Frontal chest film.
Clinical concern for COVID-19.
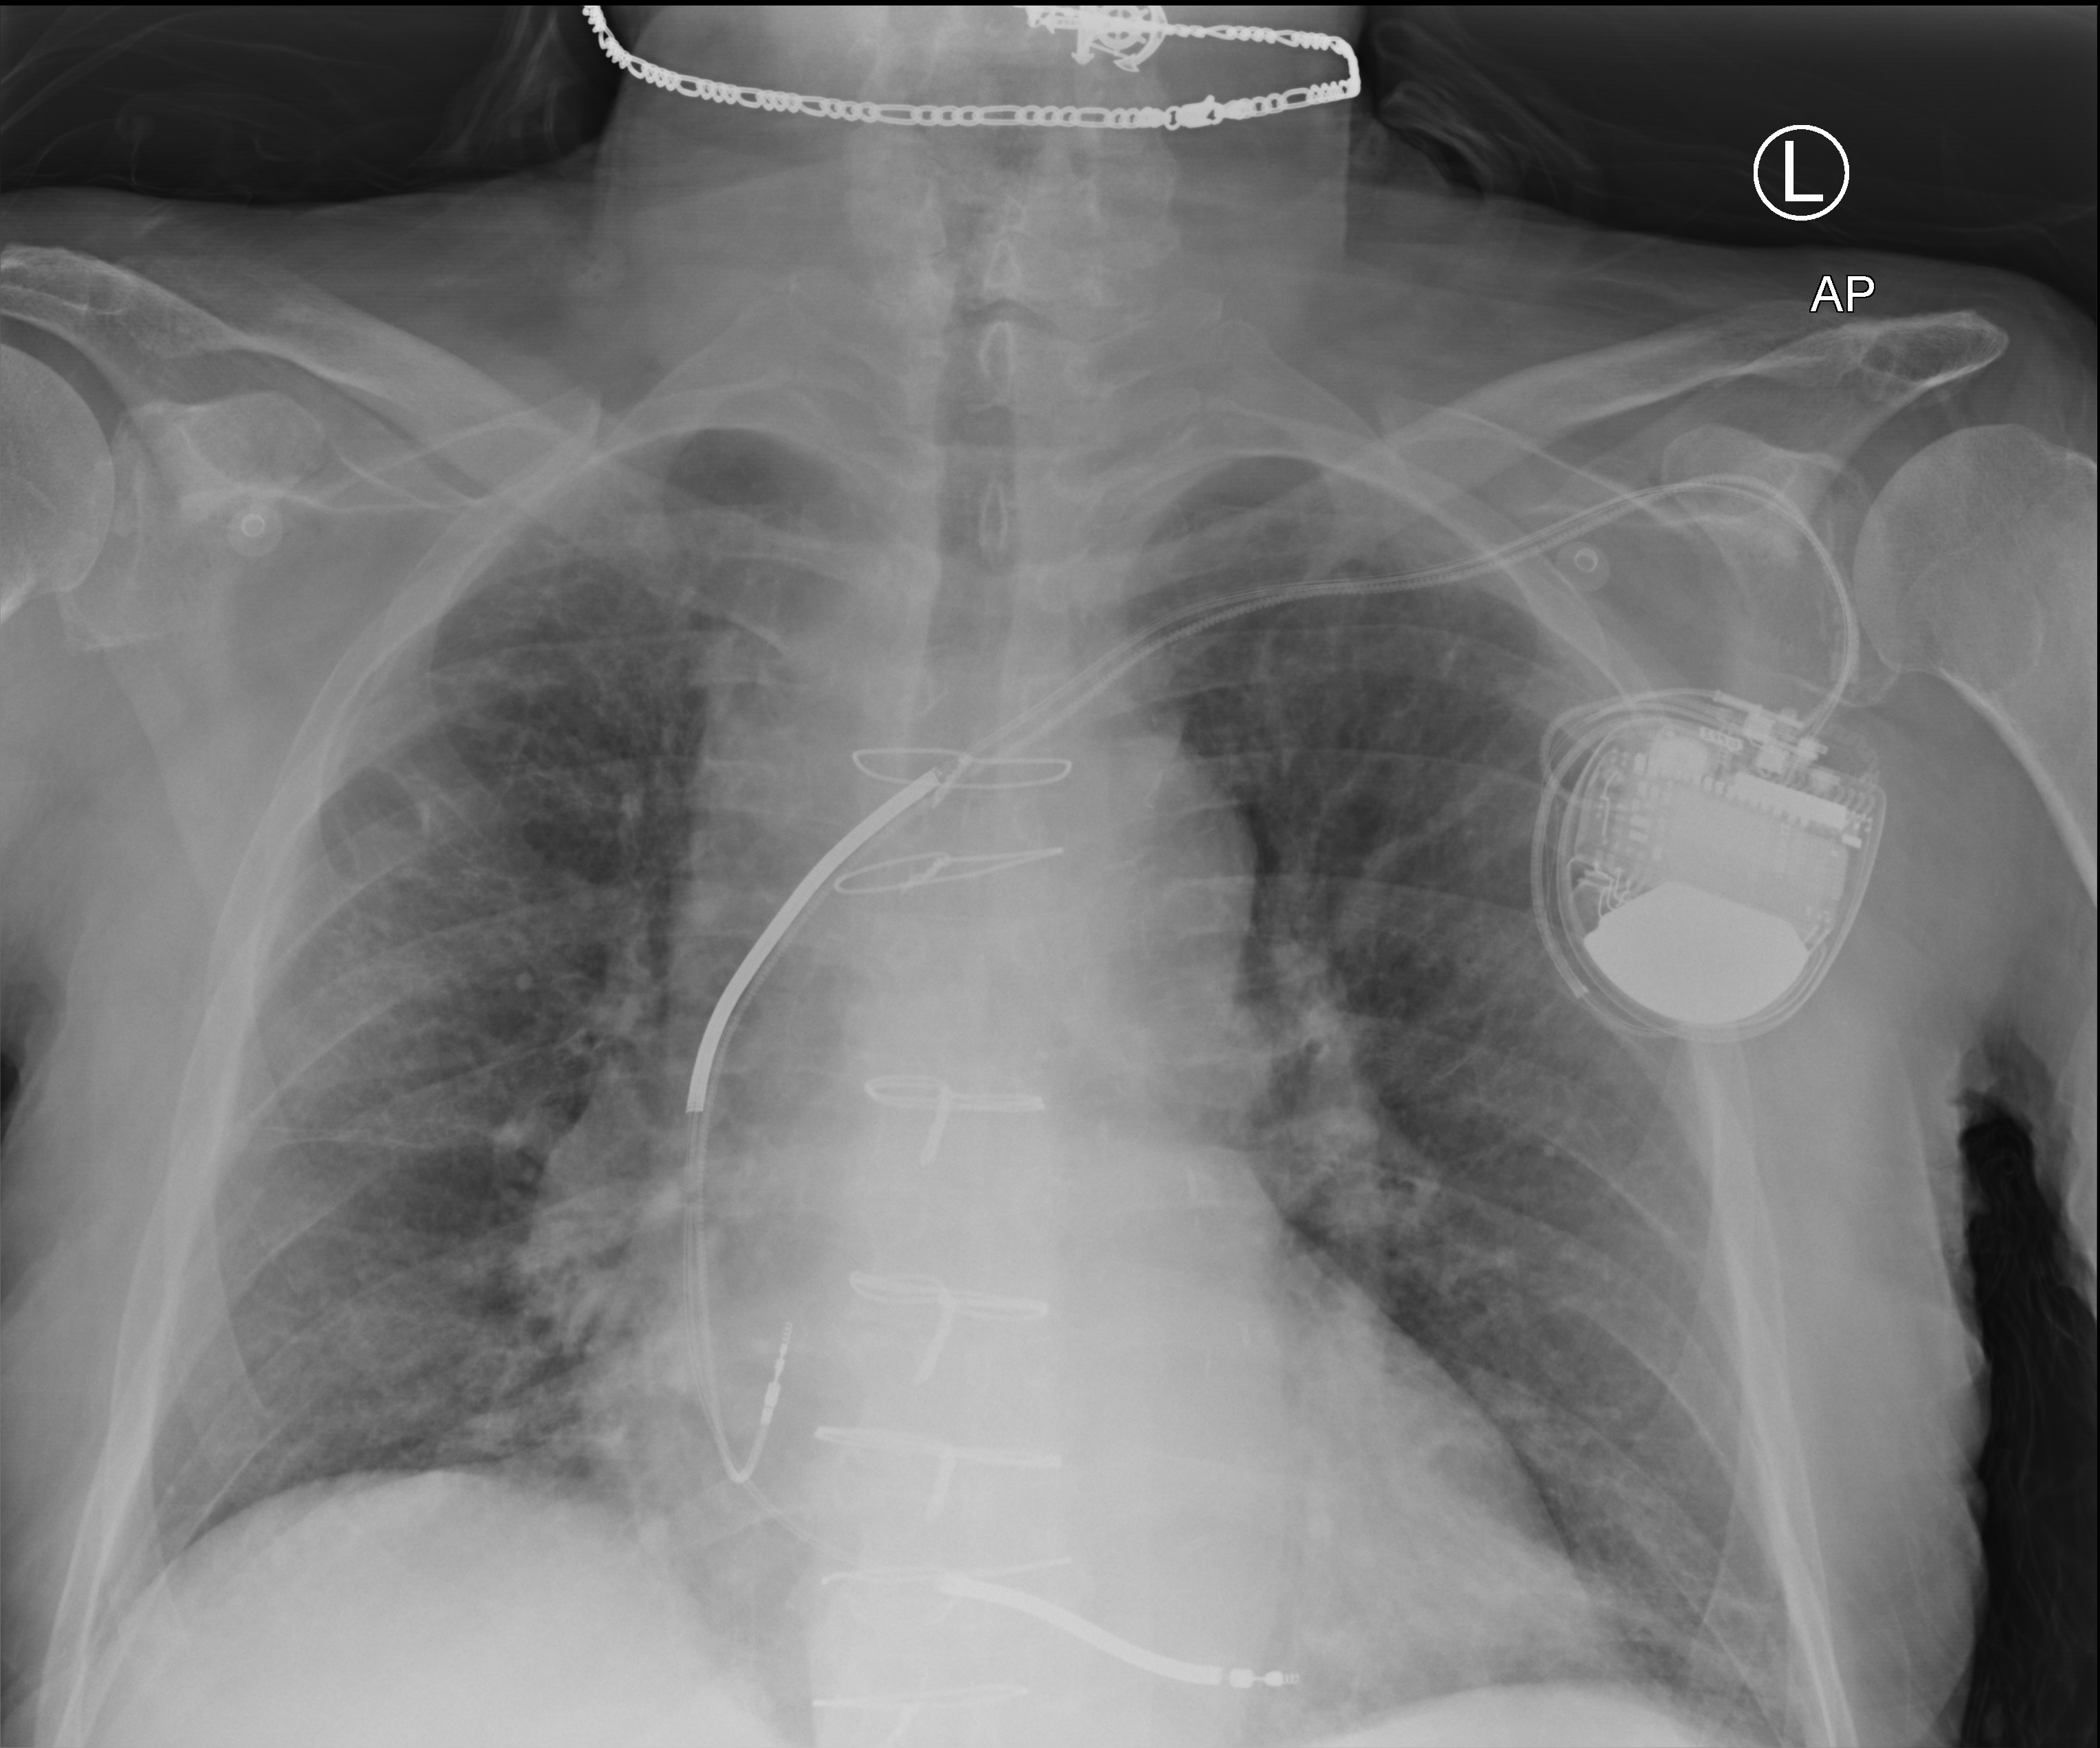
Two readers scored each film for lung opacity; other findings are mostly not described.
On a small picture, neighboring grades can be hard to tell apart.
Right lung: ground-glass opacity, involving up to 50% (readers differ). Left lung: clear to one reader; ground-glass opacity involving under 25% to the other.